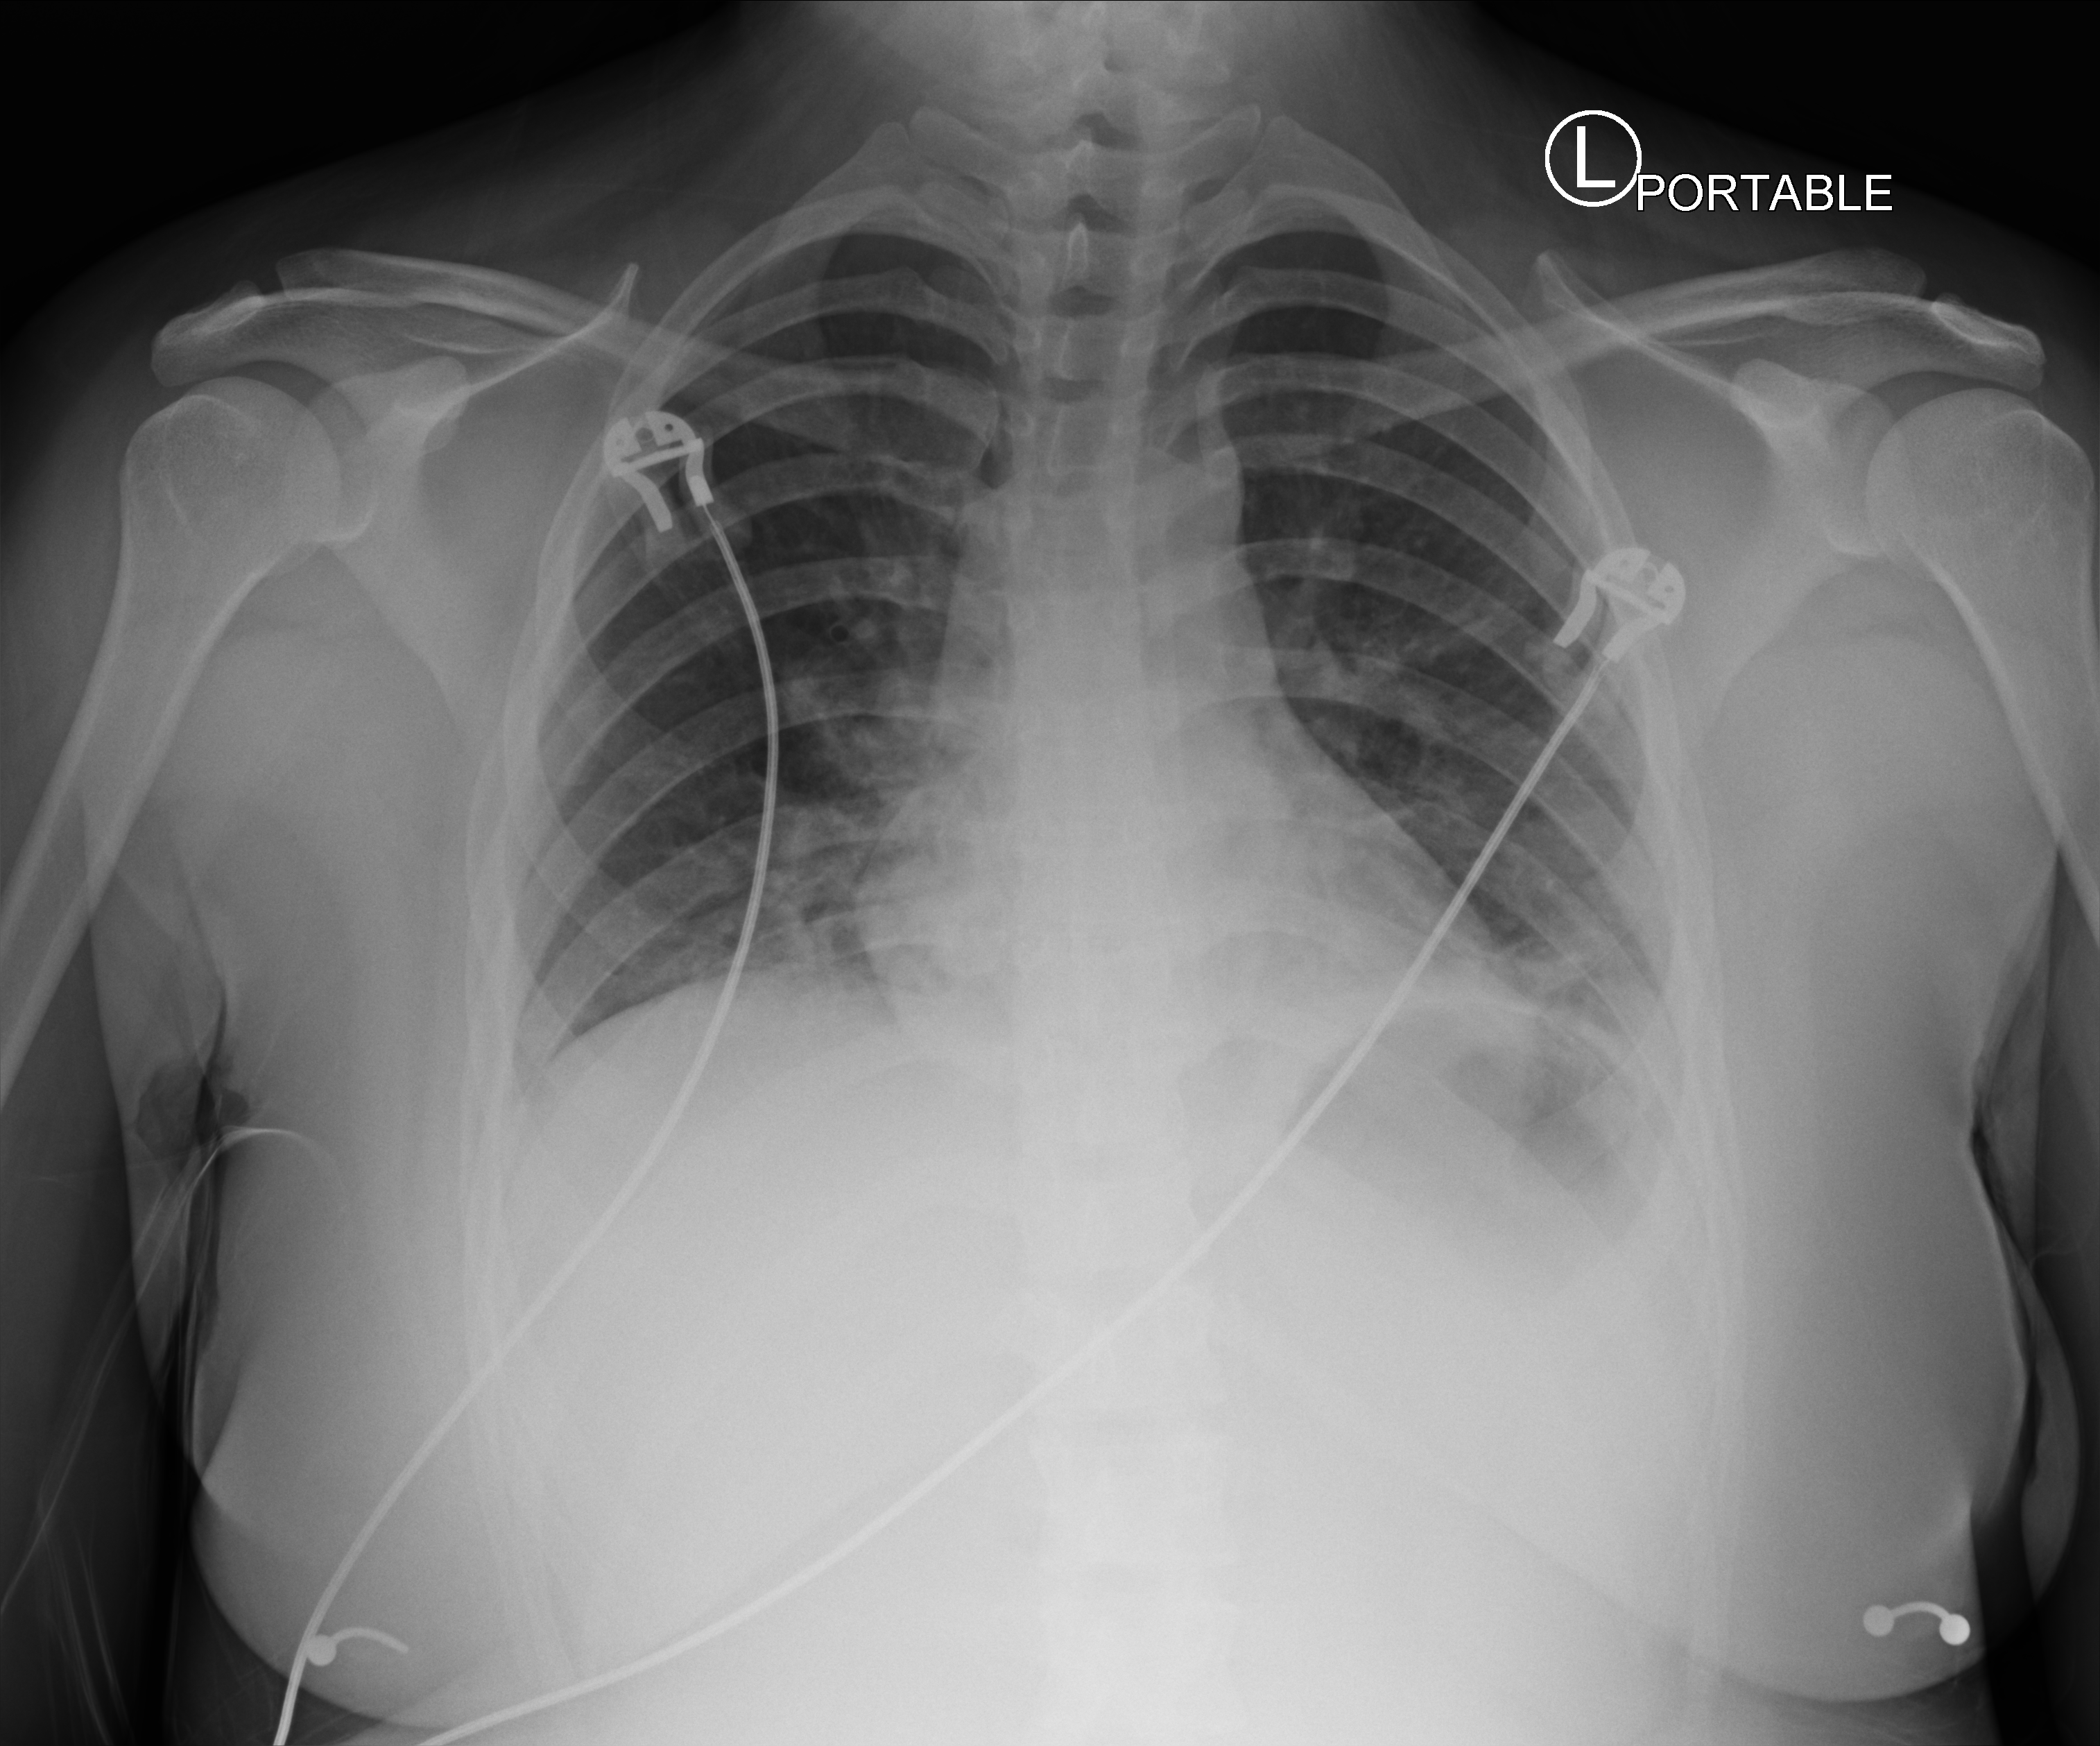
Frontal chest film.
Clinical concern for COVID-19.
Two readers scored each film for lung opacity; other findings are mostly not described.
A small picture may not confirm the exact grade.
Right lung: ground-glass opacity, involving under 25%. Left lung: one reader saw ground-glass opacity, involving under 25%; the other saw mixed opacity, mostly ground-glass, involving under 25%.